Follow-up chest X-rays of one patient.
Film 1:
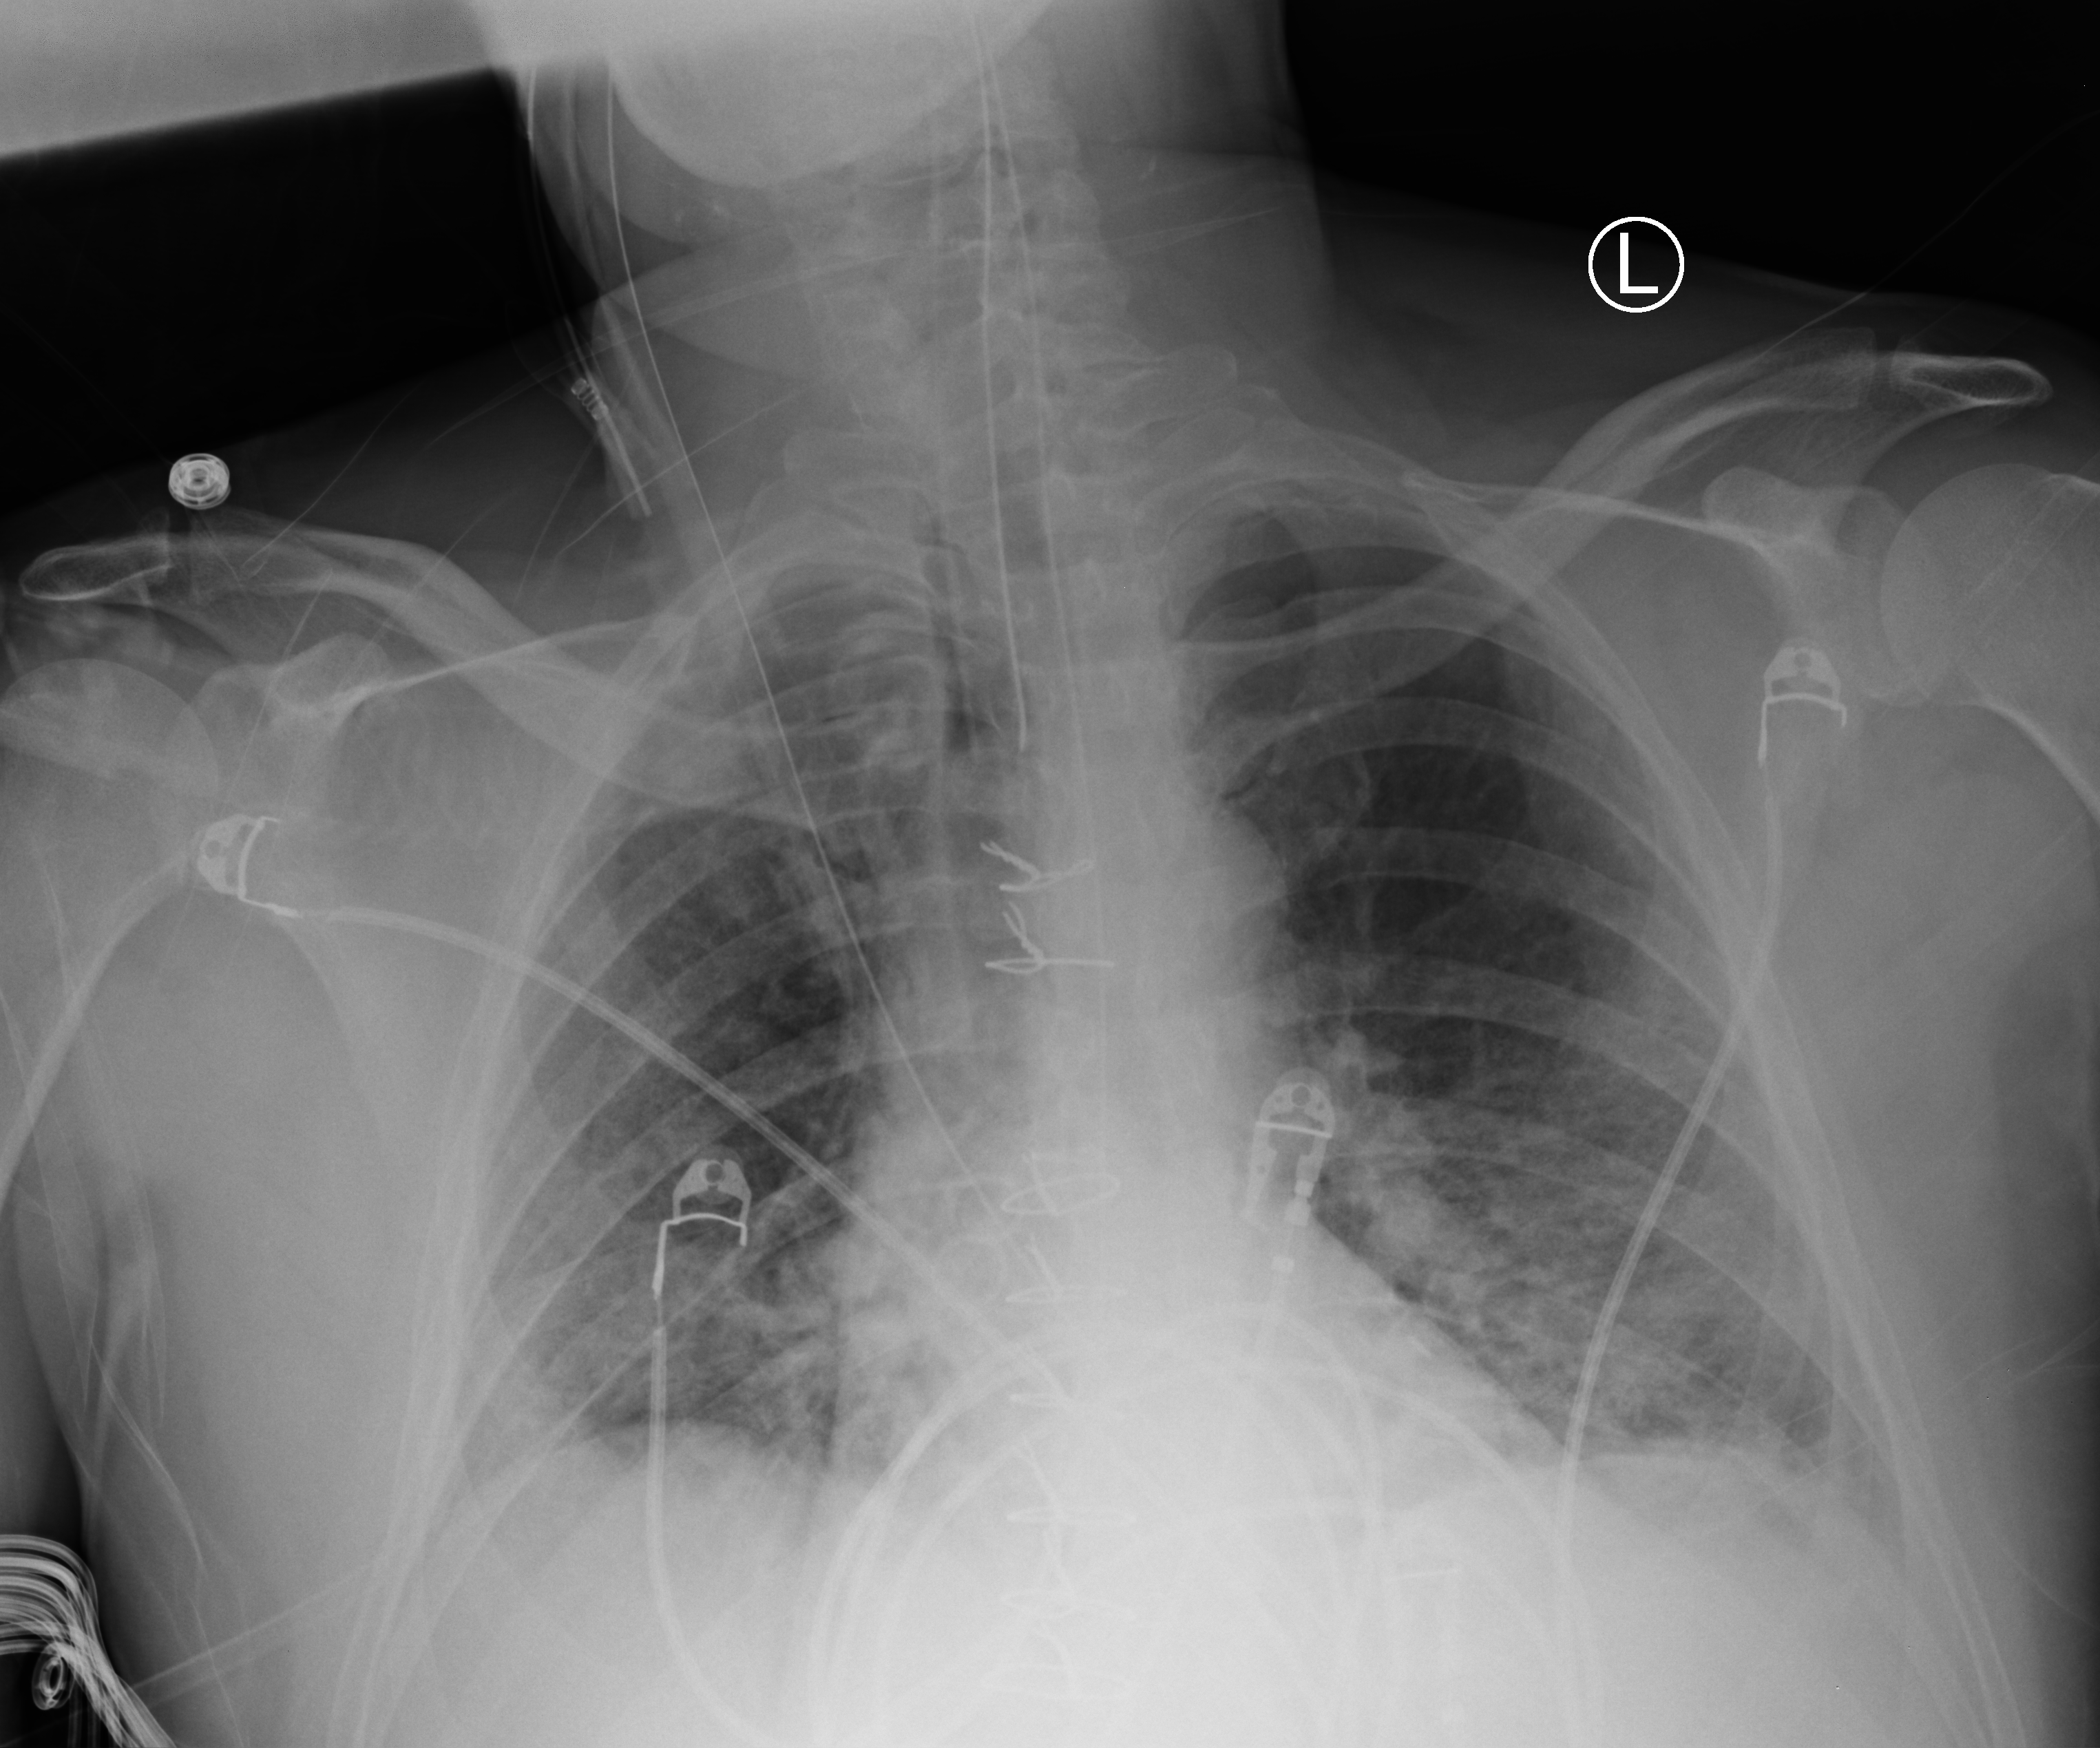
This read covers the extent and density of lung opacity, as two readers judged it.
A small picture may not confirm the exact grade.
Right lung: ground-glass opacity, involving 25–75% (readers differ). Left lung: one reader saw ground-glass opacity, involving 25–50%; the other saw mixed opacity, mostly ground-glass, involving 25–50%.
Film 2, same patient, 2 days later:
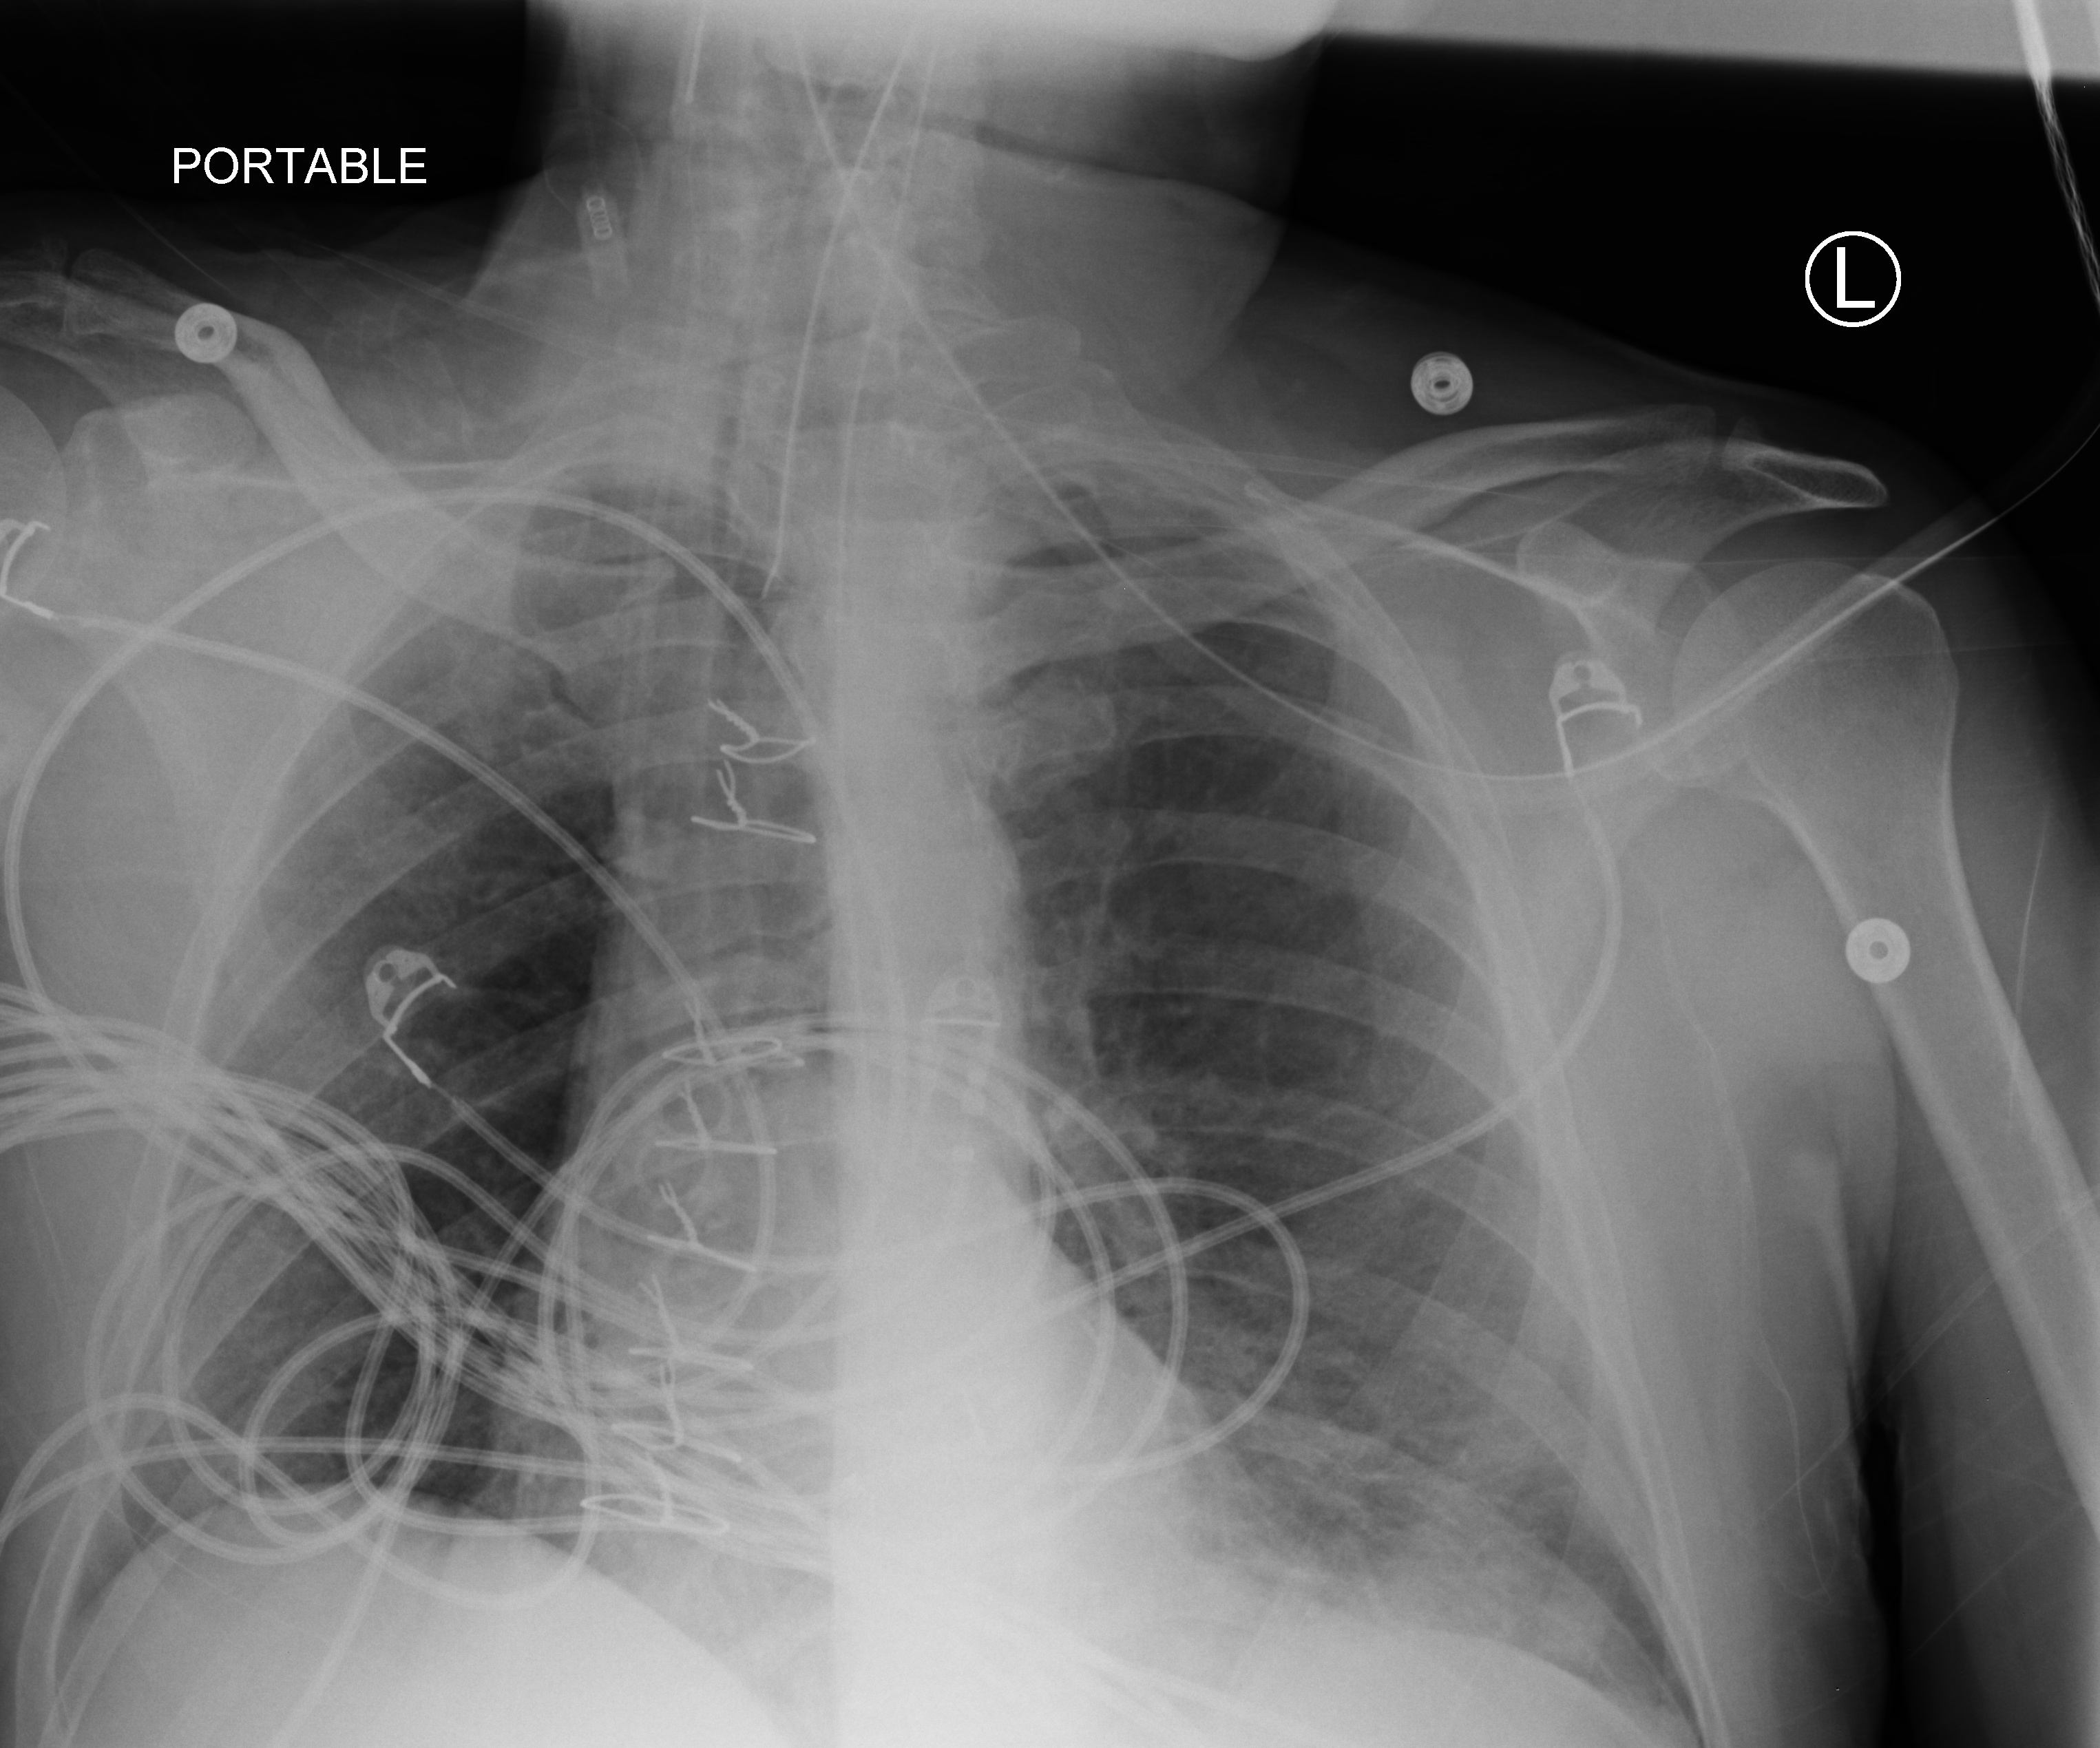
Right lung: ground-glass opacity, involving under 25%. Left lung: ground-glass opacity, involving up to 50% (readers differ).
Mean total extent fell from 4.5 of 8 on the first film to 2.5 on the last.